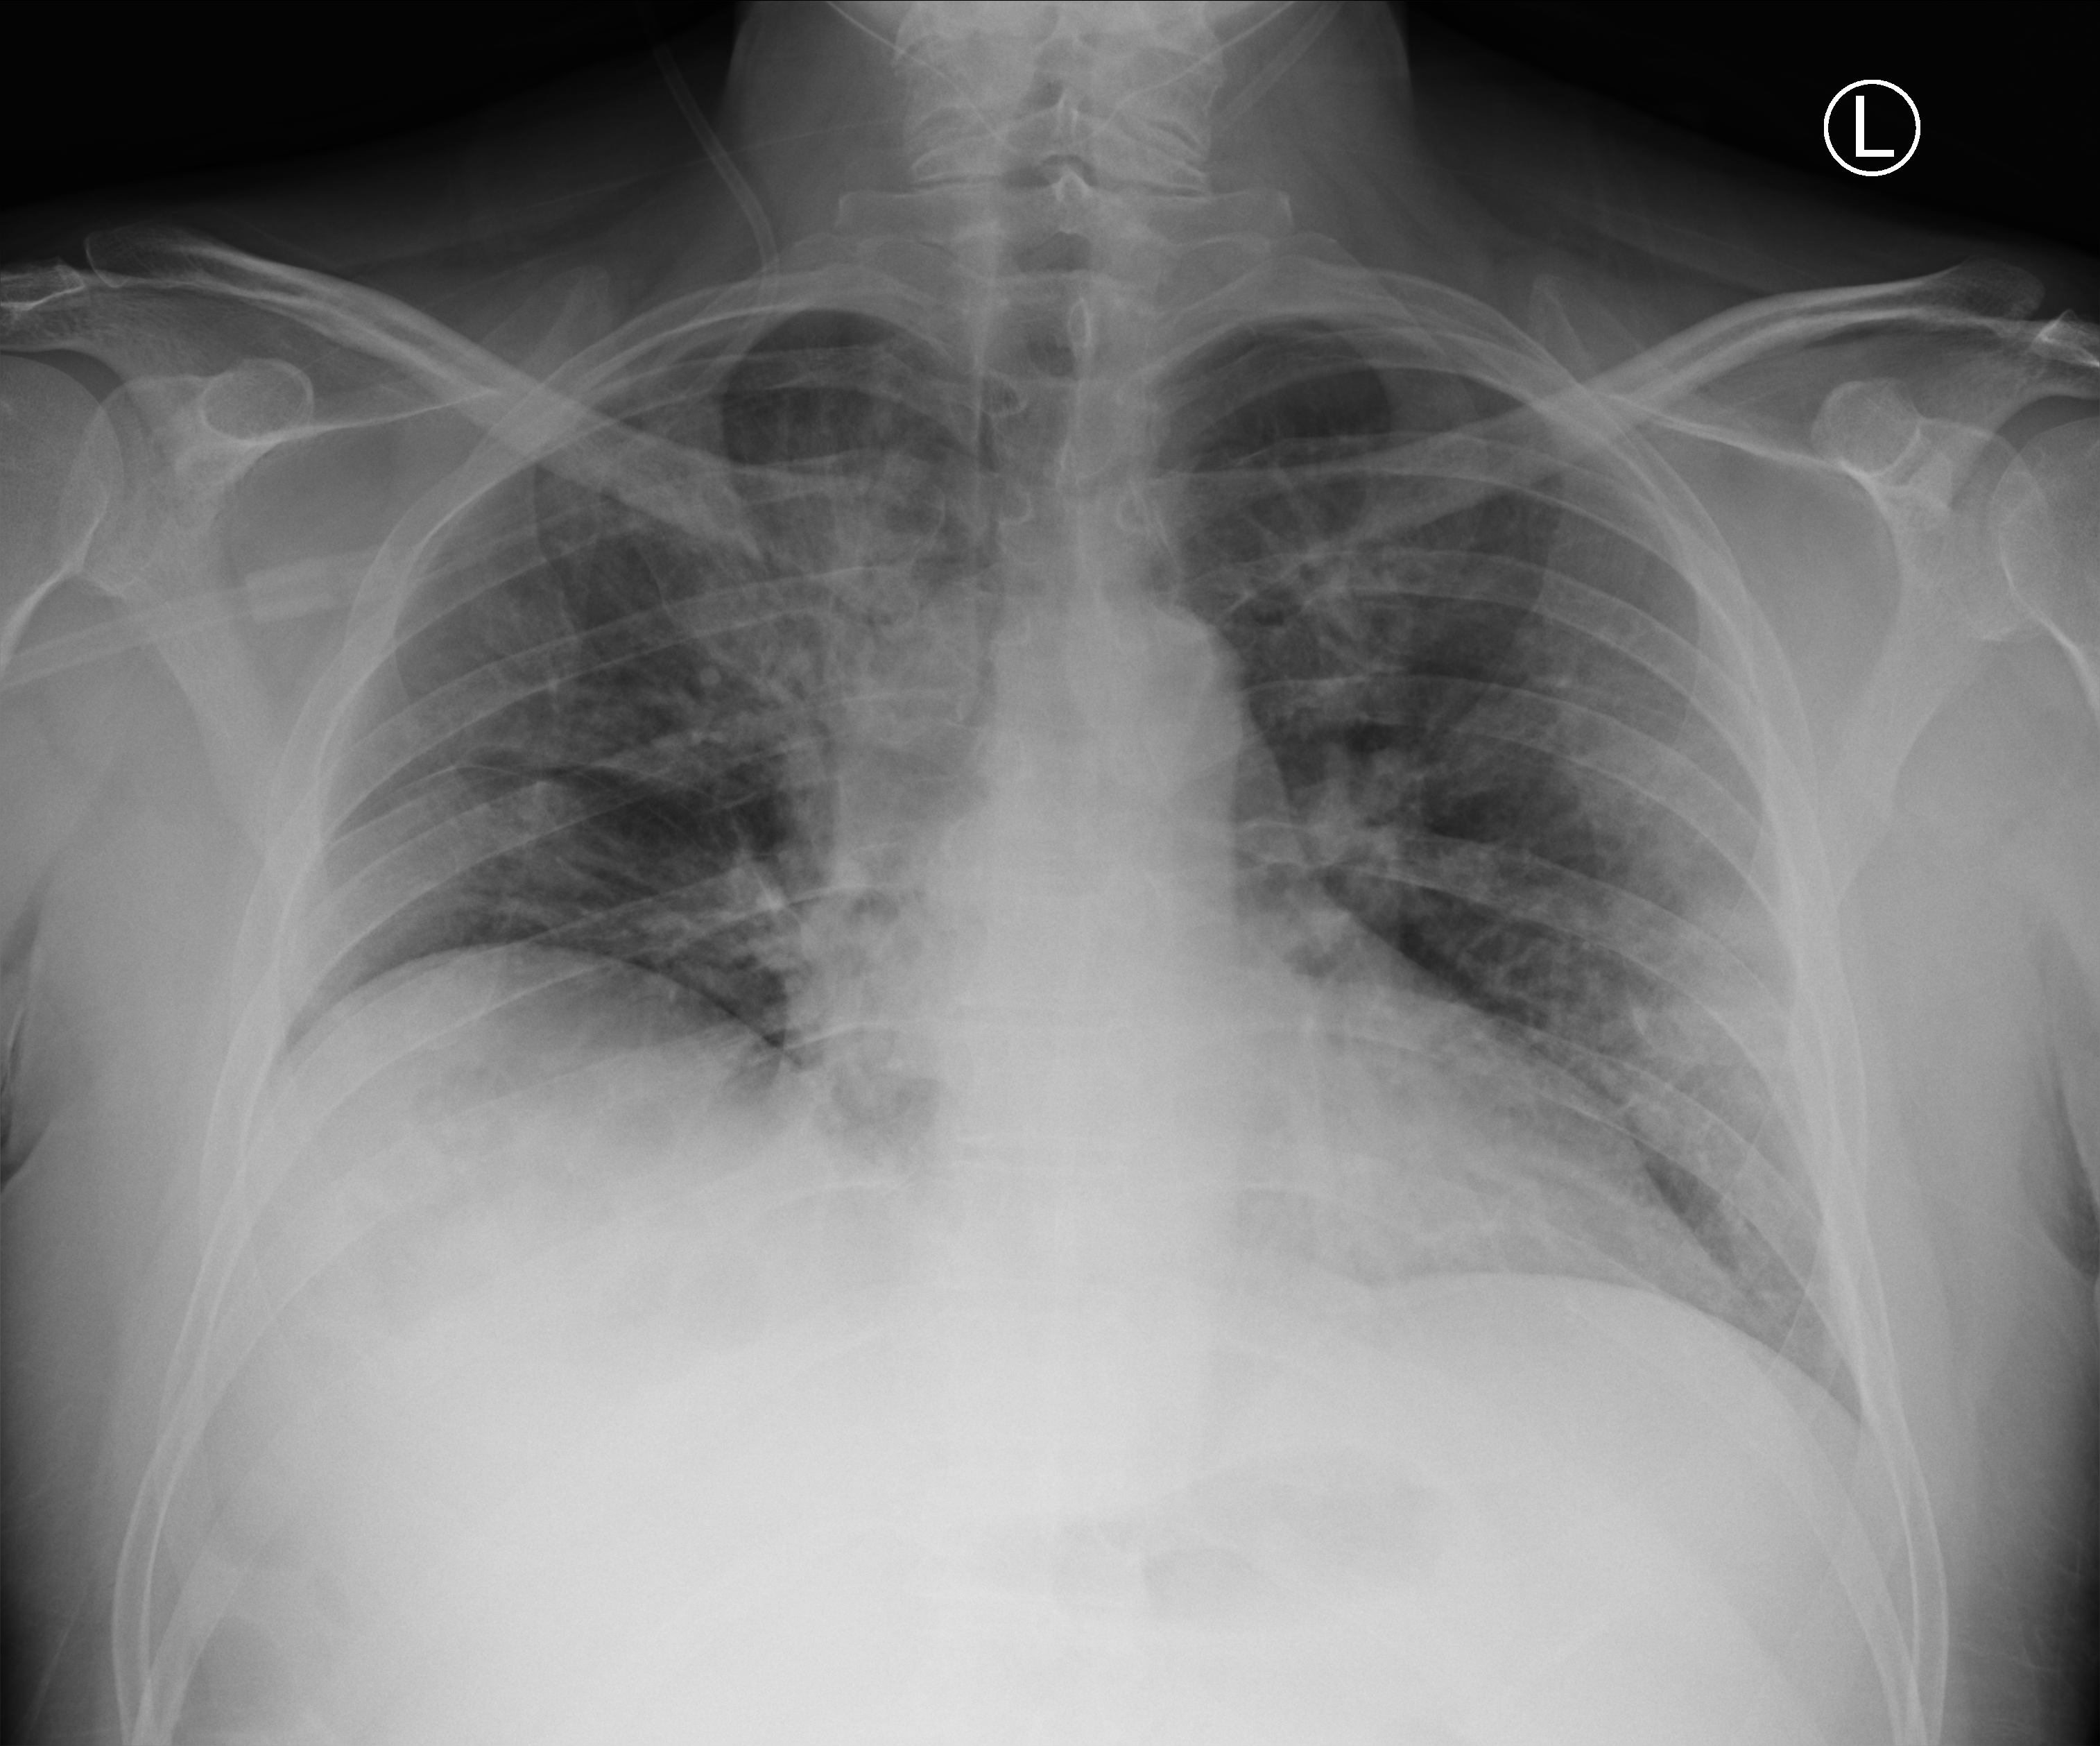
Chest X-ray, frontal view.
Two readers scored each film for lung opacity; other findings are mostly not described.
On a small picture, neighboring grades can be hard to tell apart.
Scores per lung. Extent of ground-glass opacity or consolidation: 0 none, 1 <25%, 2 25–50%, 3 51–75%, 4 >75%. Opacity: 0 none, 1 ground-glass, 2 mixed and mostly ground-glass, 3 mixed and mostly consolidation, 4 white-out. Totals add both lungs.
{"reads": [{"right_extent": 4, "right_opacity": 2, "left_extent": 3, "left_opacity": 1}, {"right_extent": 4, "right_opacity": 2, "left_extent": 3, "left_opacity": 2}]}